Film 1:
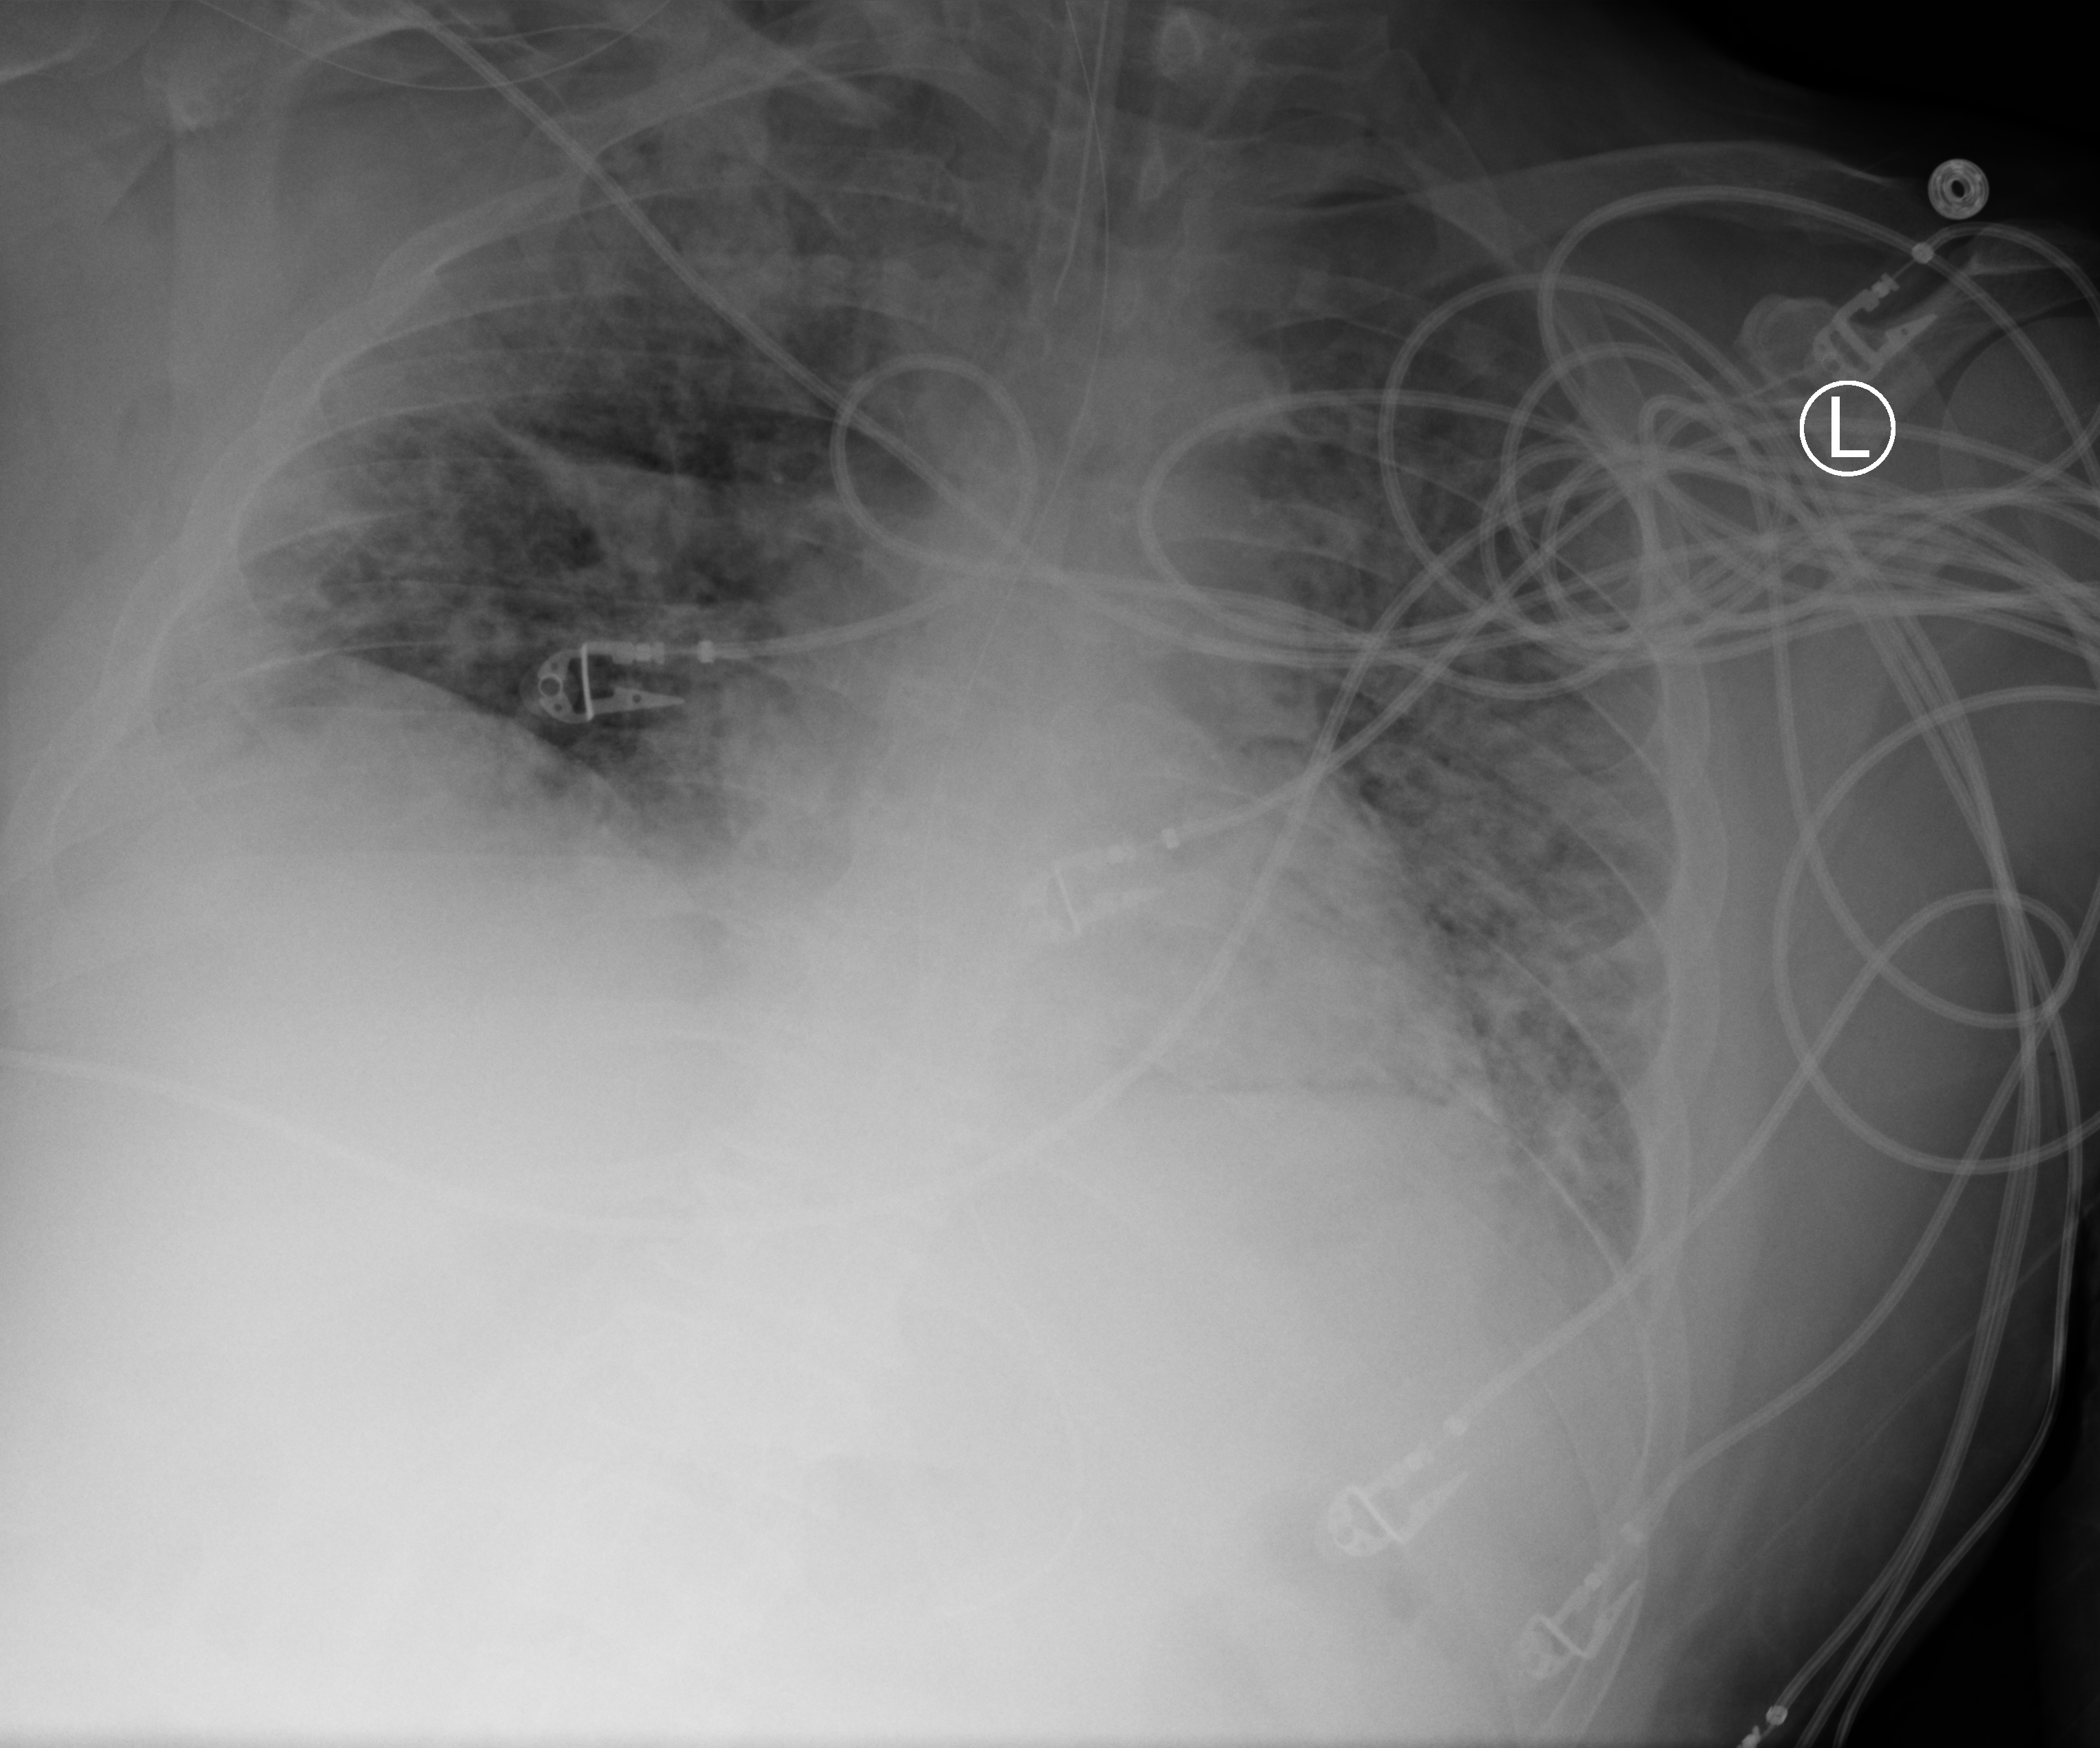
Frontal chest radiograph.
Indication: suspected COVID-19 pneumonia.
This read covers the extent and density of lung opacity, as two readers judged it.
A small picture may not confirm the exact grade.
Right lung: mixed opacity, mostly ground-glass, involving over 75%. Left lung: mixed opacity, mostly ground-glass, involving over 75%.
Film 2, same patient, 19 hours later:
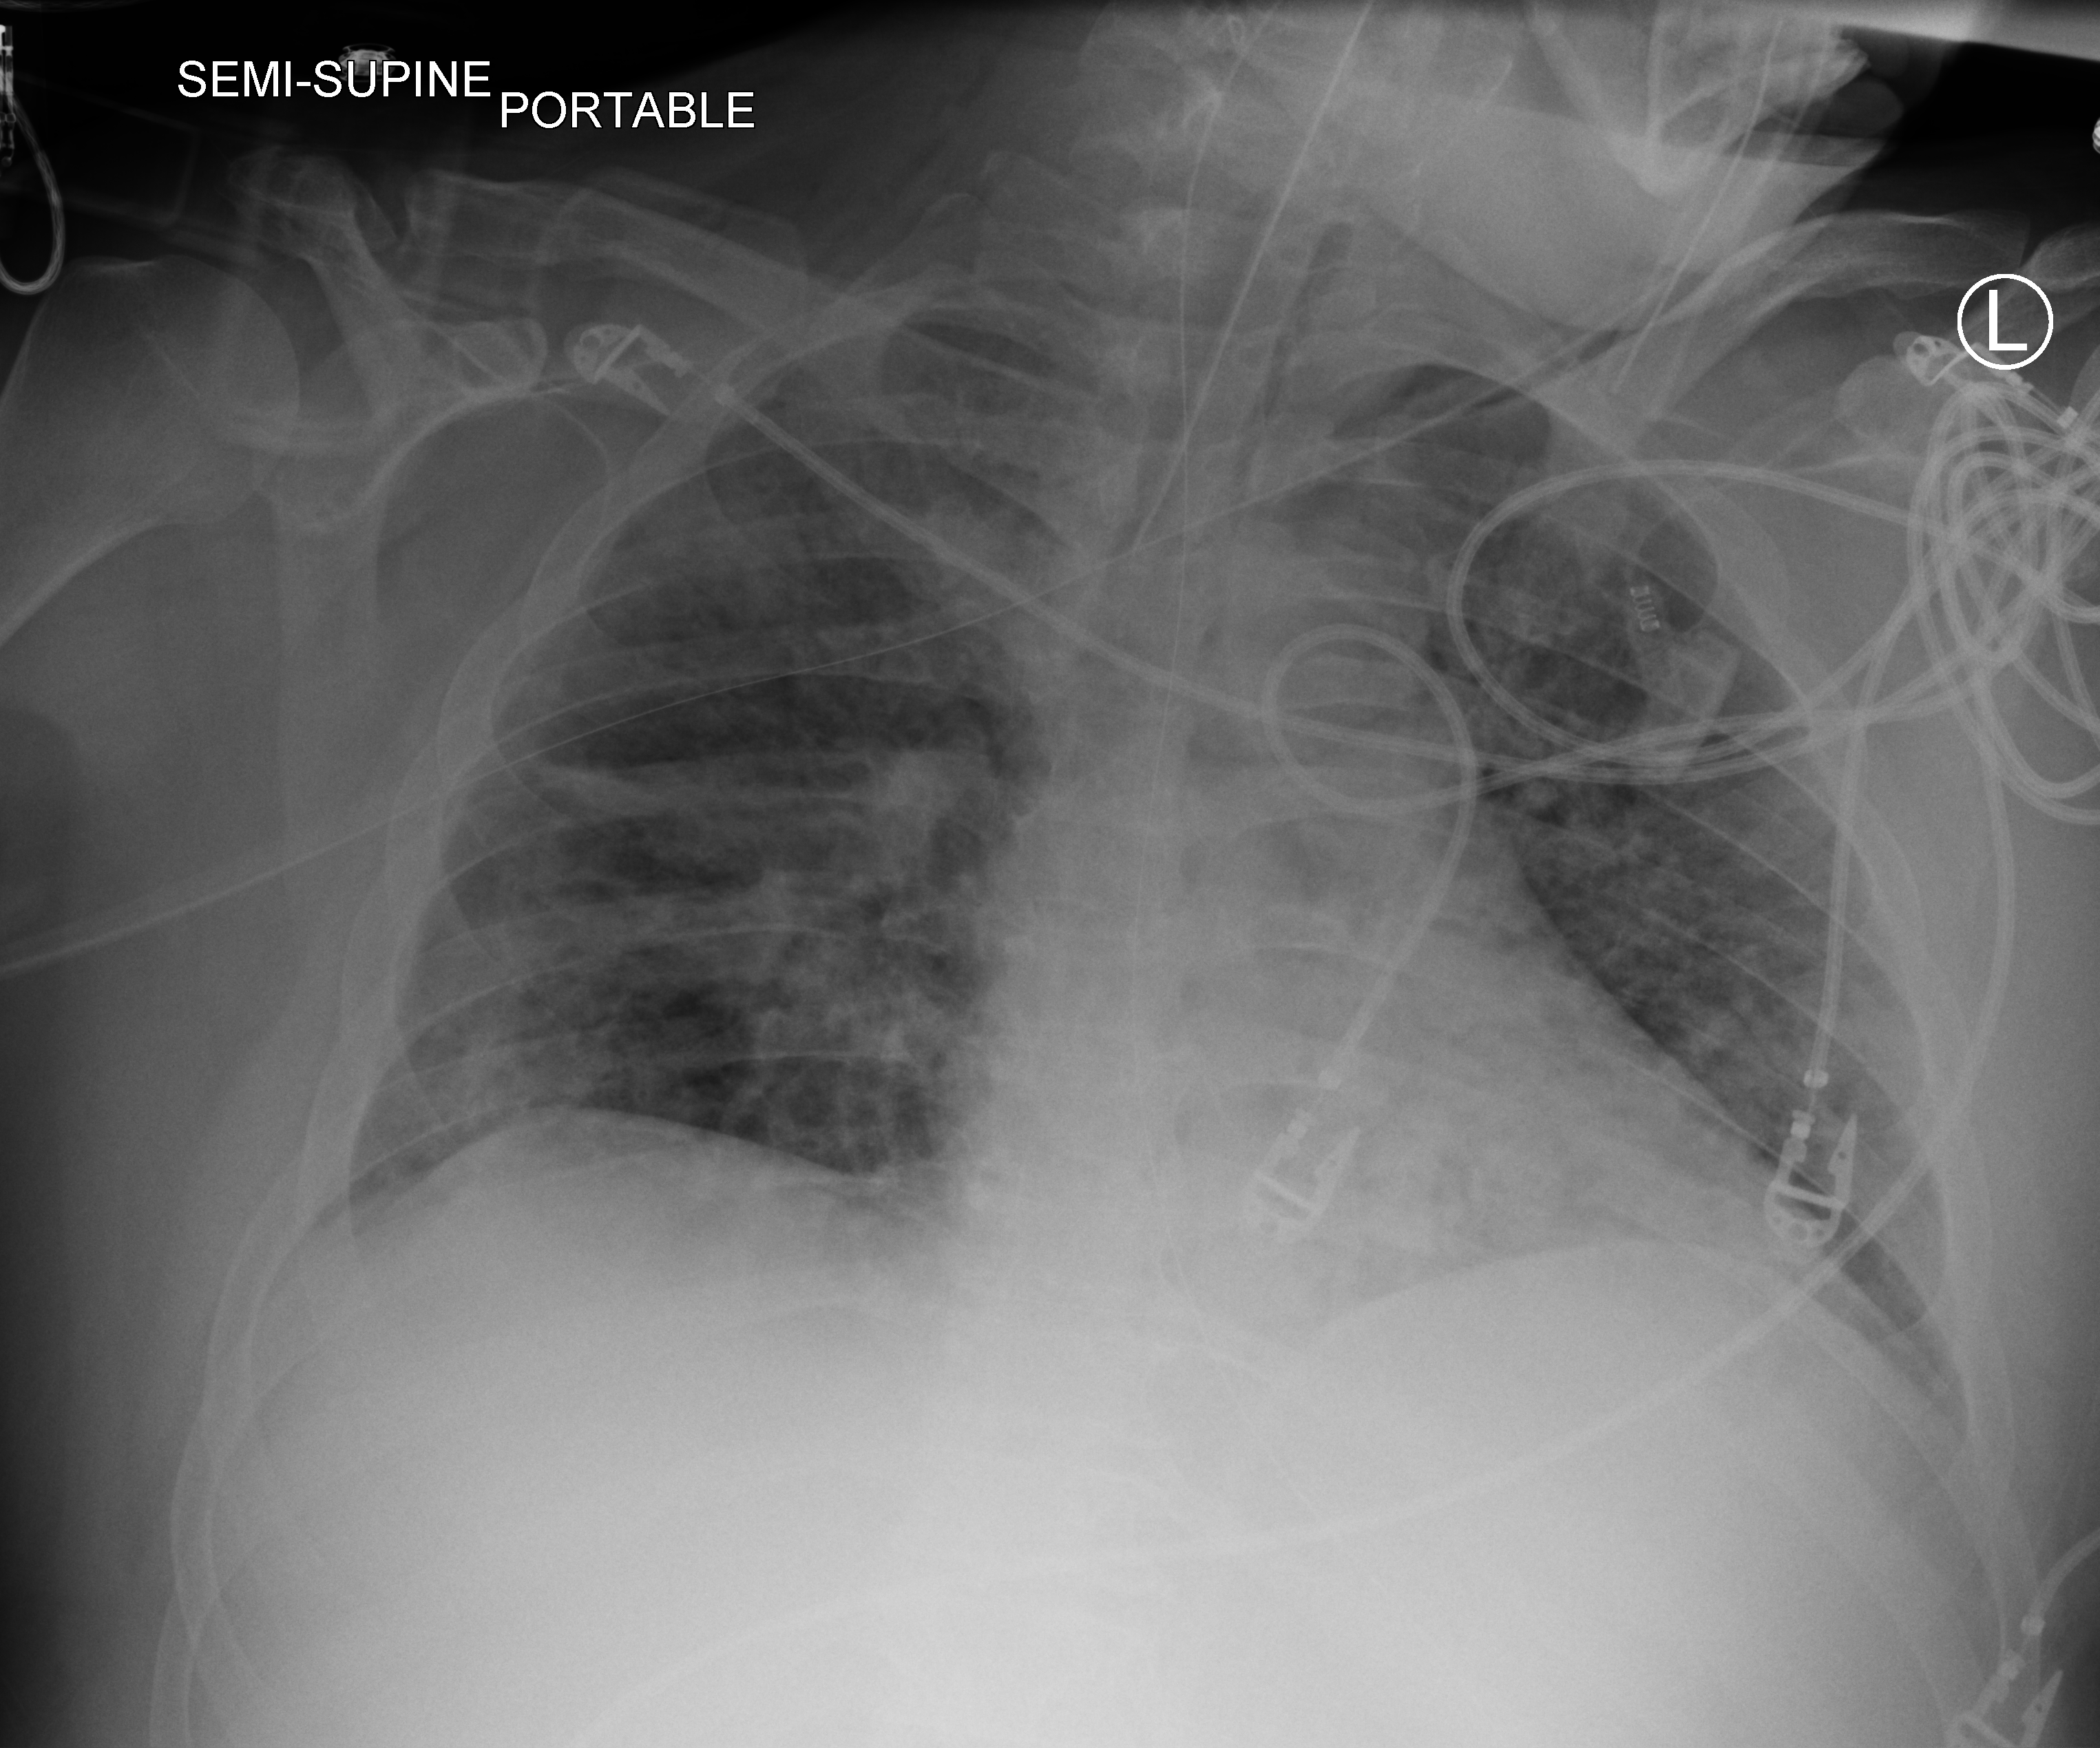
Right lung: mixed opacity, mostly ground-glass, involving over 75%. Left lung: mixed opacity, mostly ground-glass, involving over 75%.
The first and last films have the same mean total extent, 8 of 8.